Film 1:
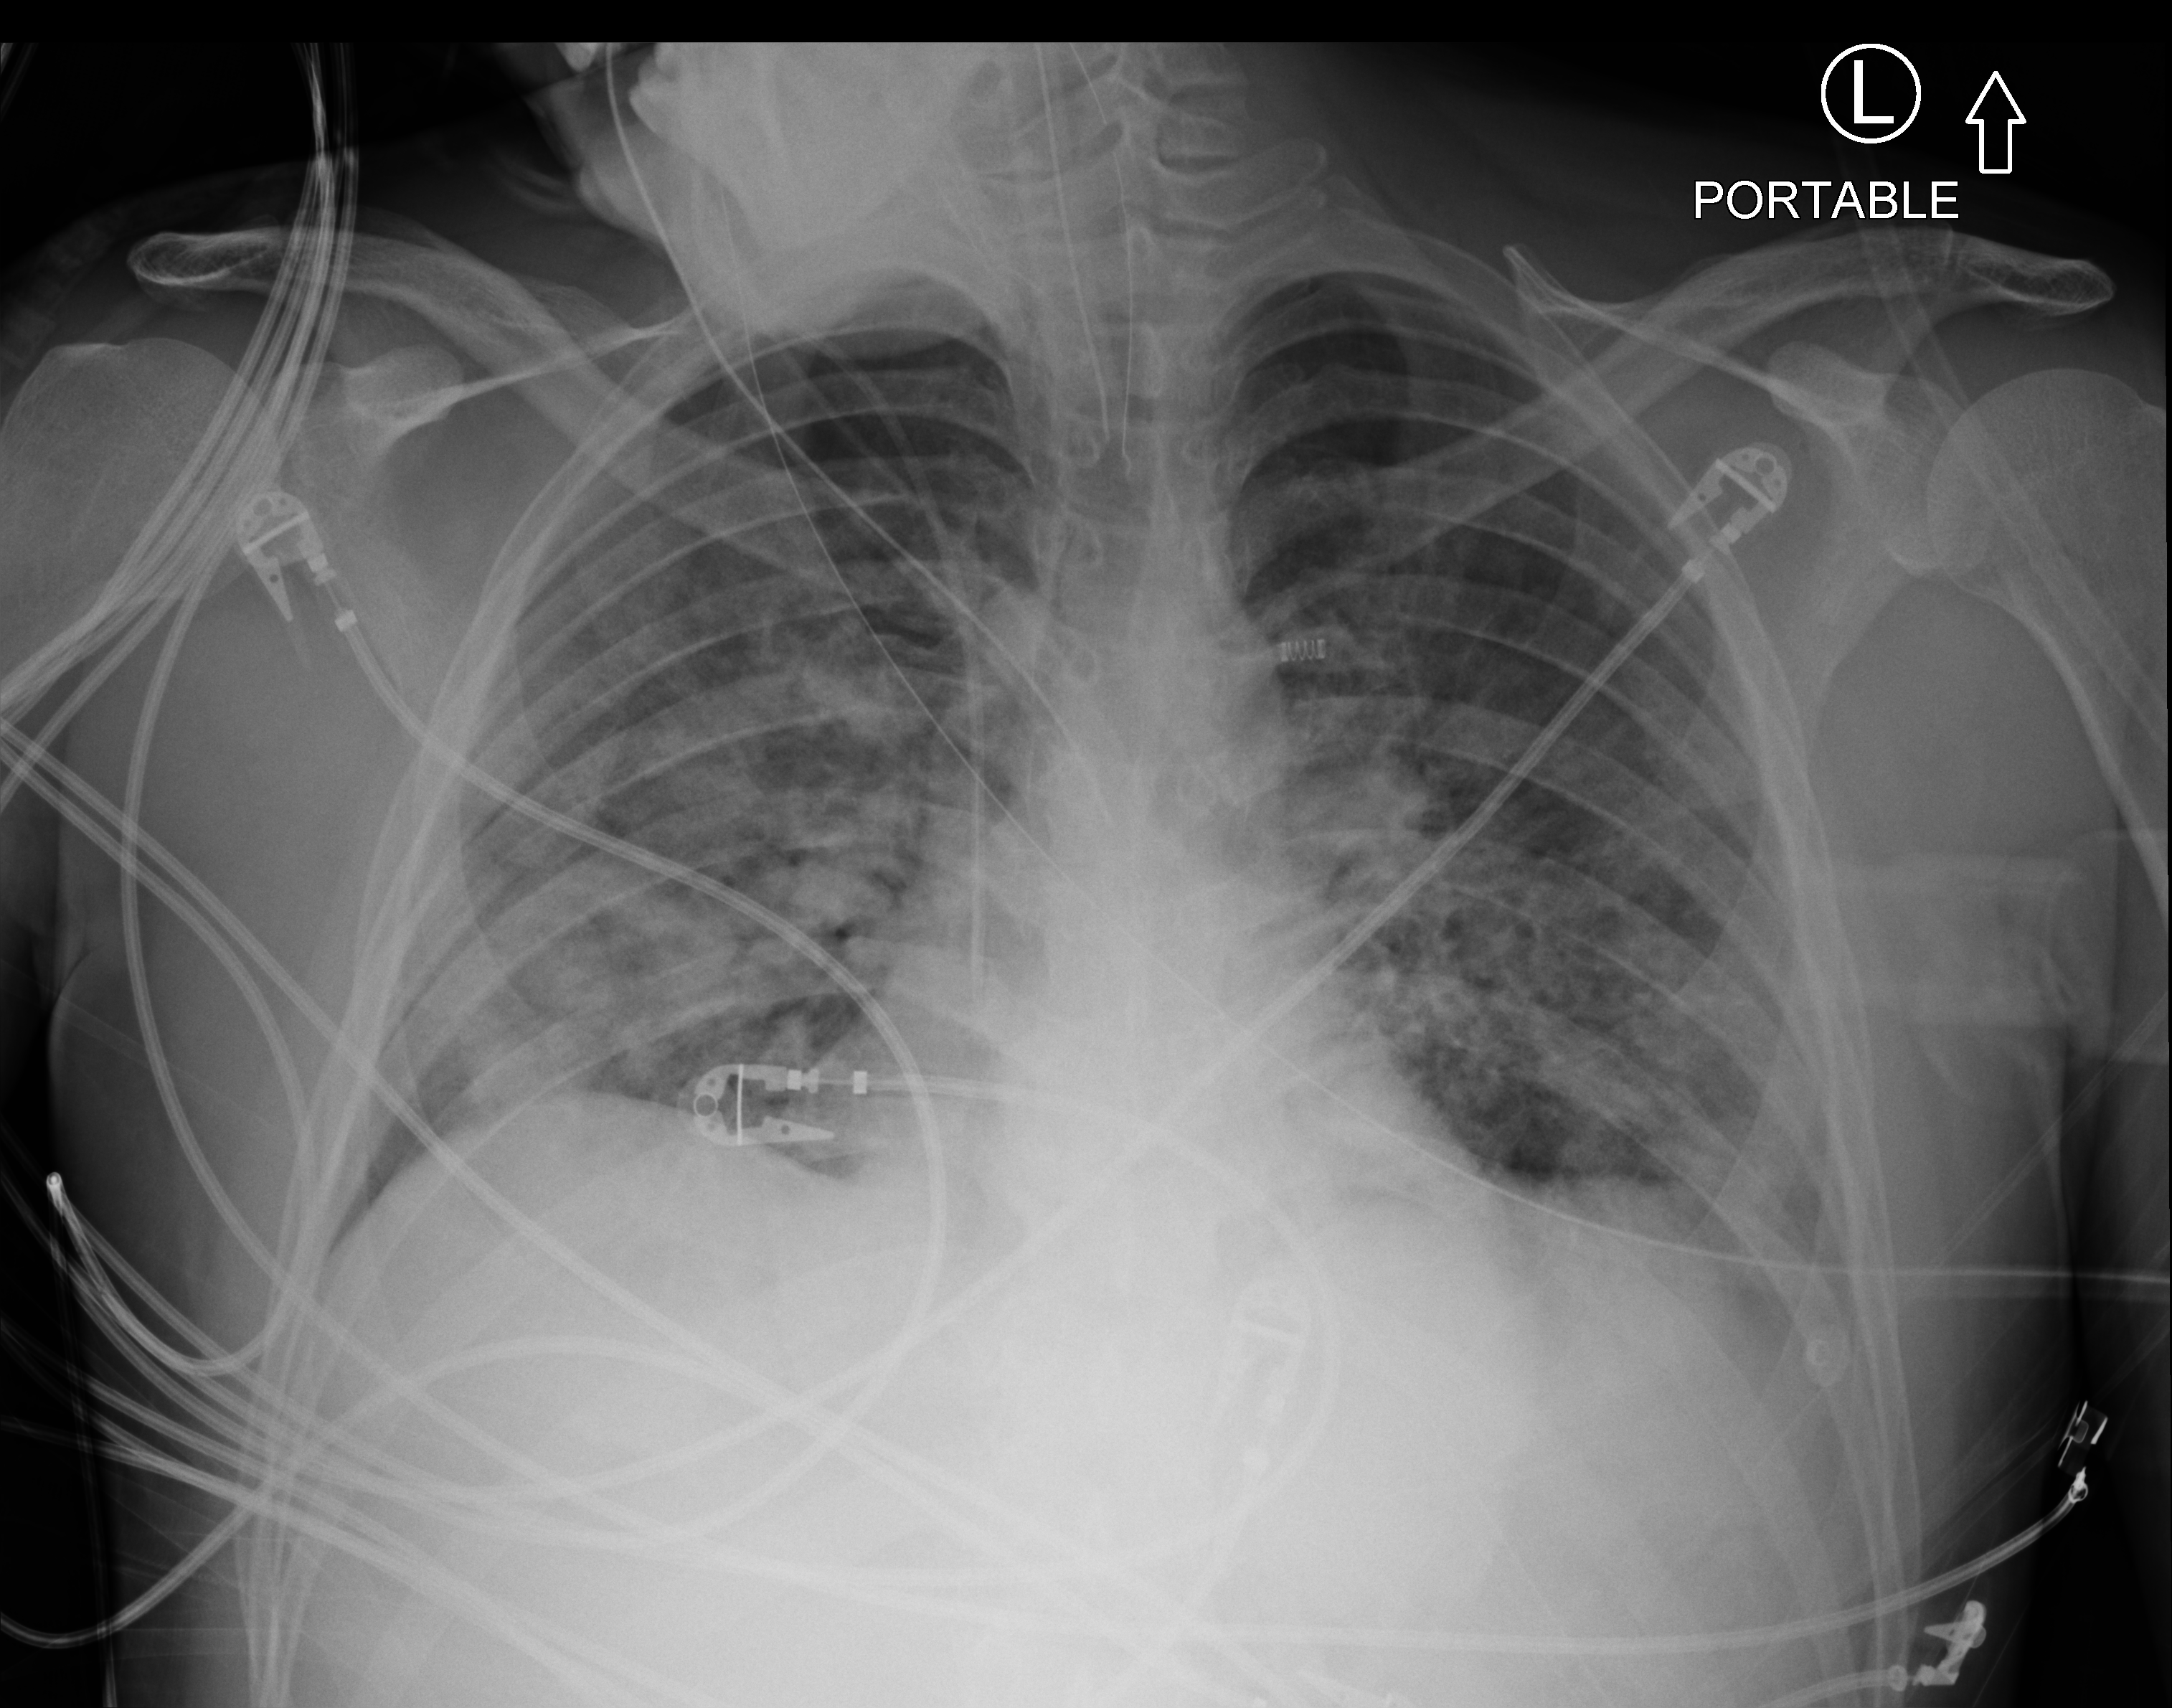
Frontal chest radiograph.
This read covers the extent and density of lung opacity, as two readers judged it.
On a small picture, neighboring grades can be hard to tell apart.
Right lung: mixed opacity, mostly ground-glass, involving 51–75%. Left lung: ground-glass opacity, involving 25–50%.
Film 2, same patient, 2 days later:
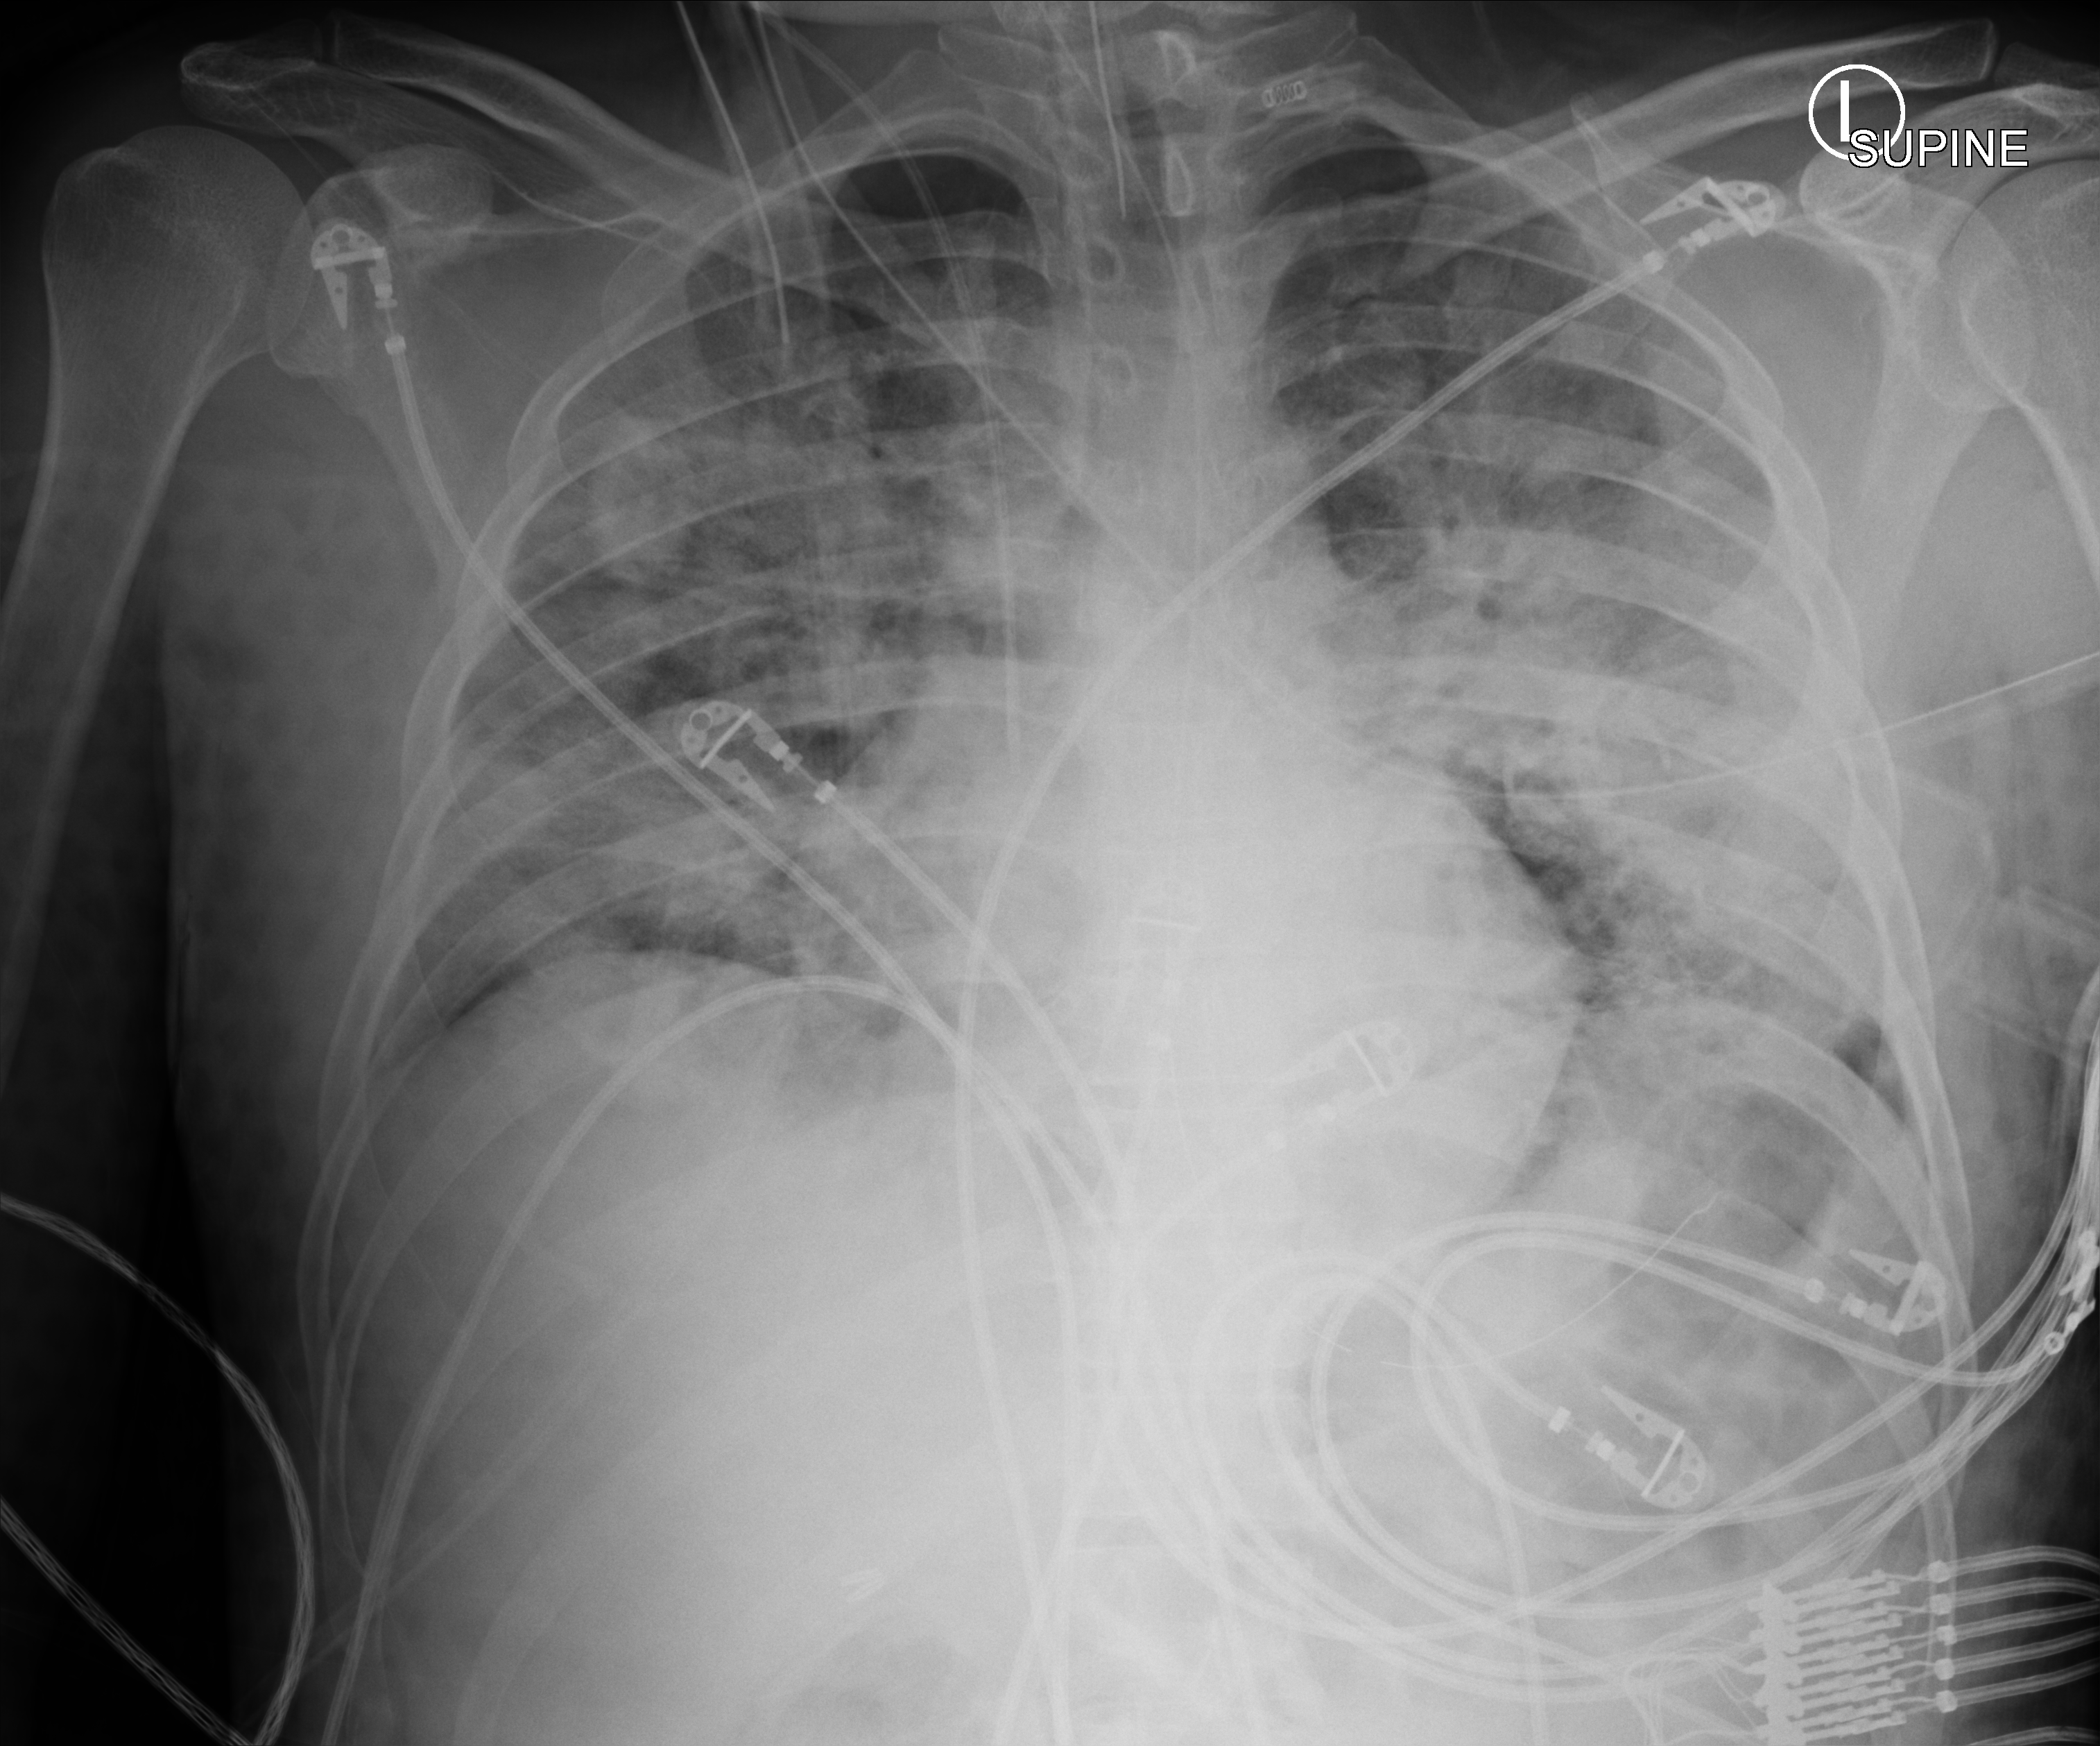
Right lung: mixed opacity, mostly consolidation, involving over 75%. Left lung: mixed opacity, mostly consolidation, involving 51–100% (readers differ).
Mean total extent rose from 5 of 8 on the first film to 7.5 on the last.